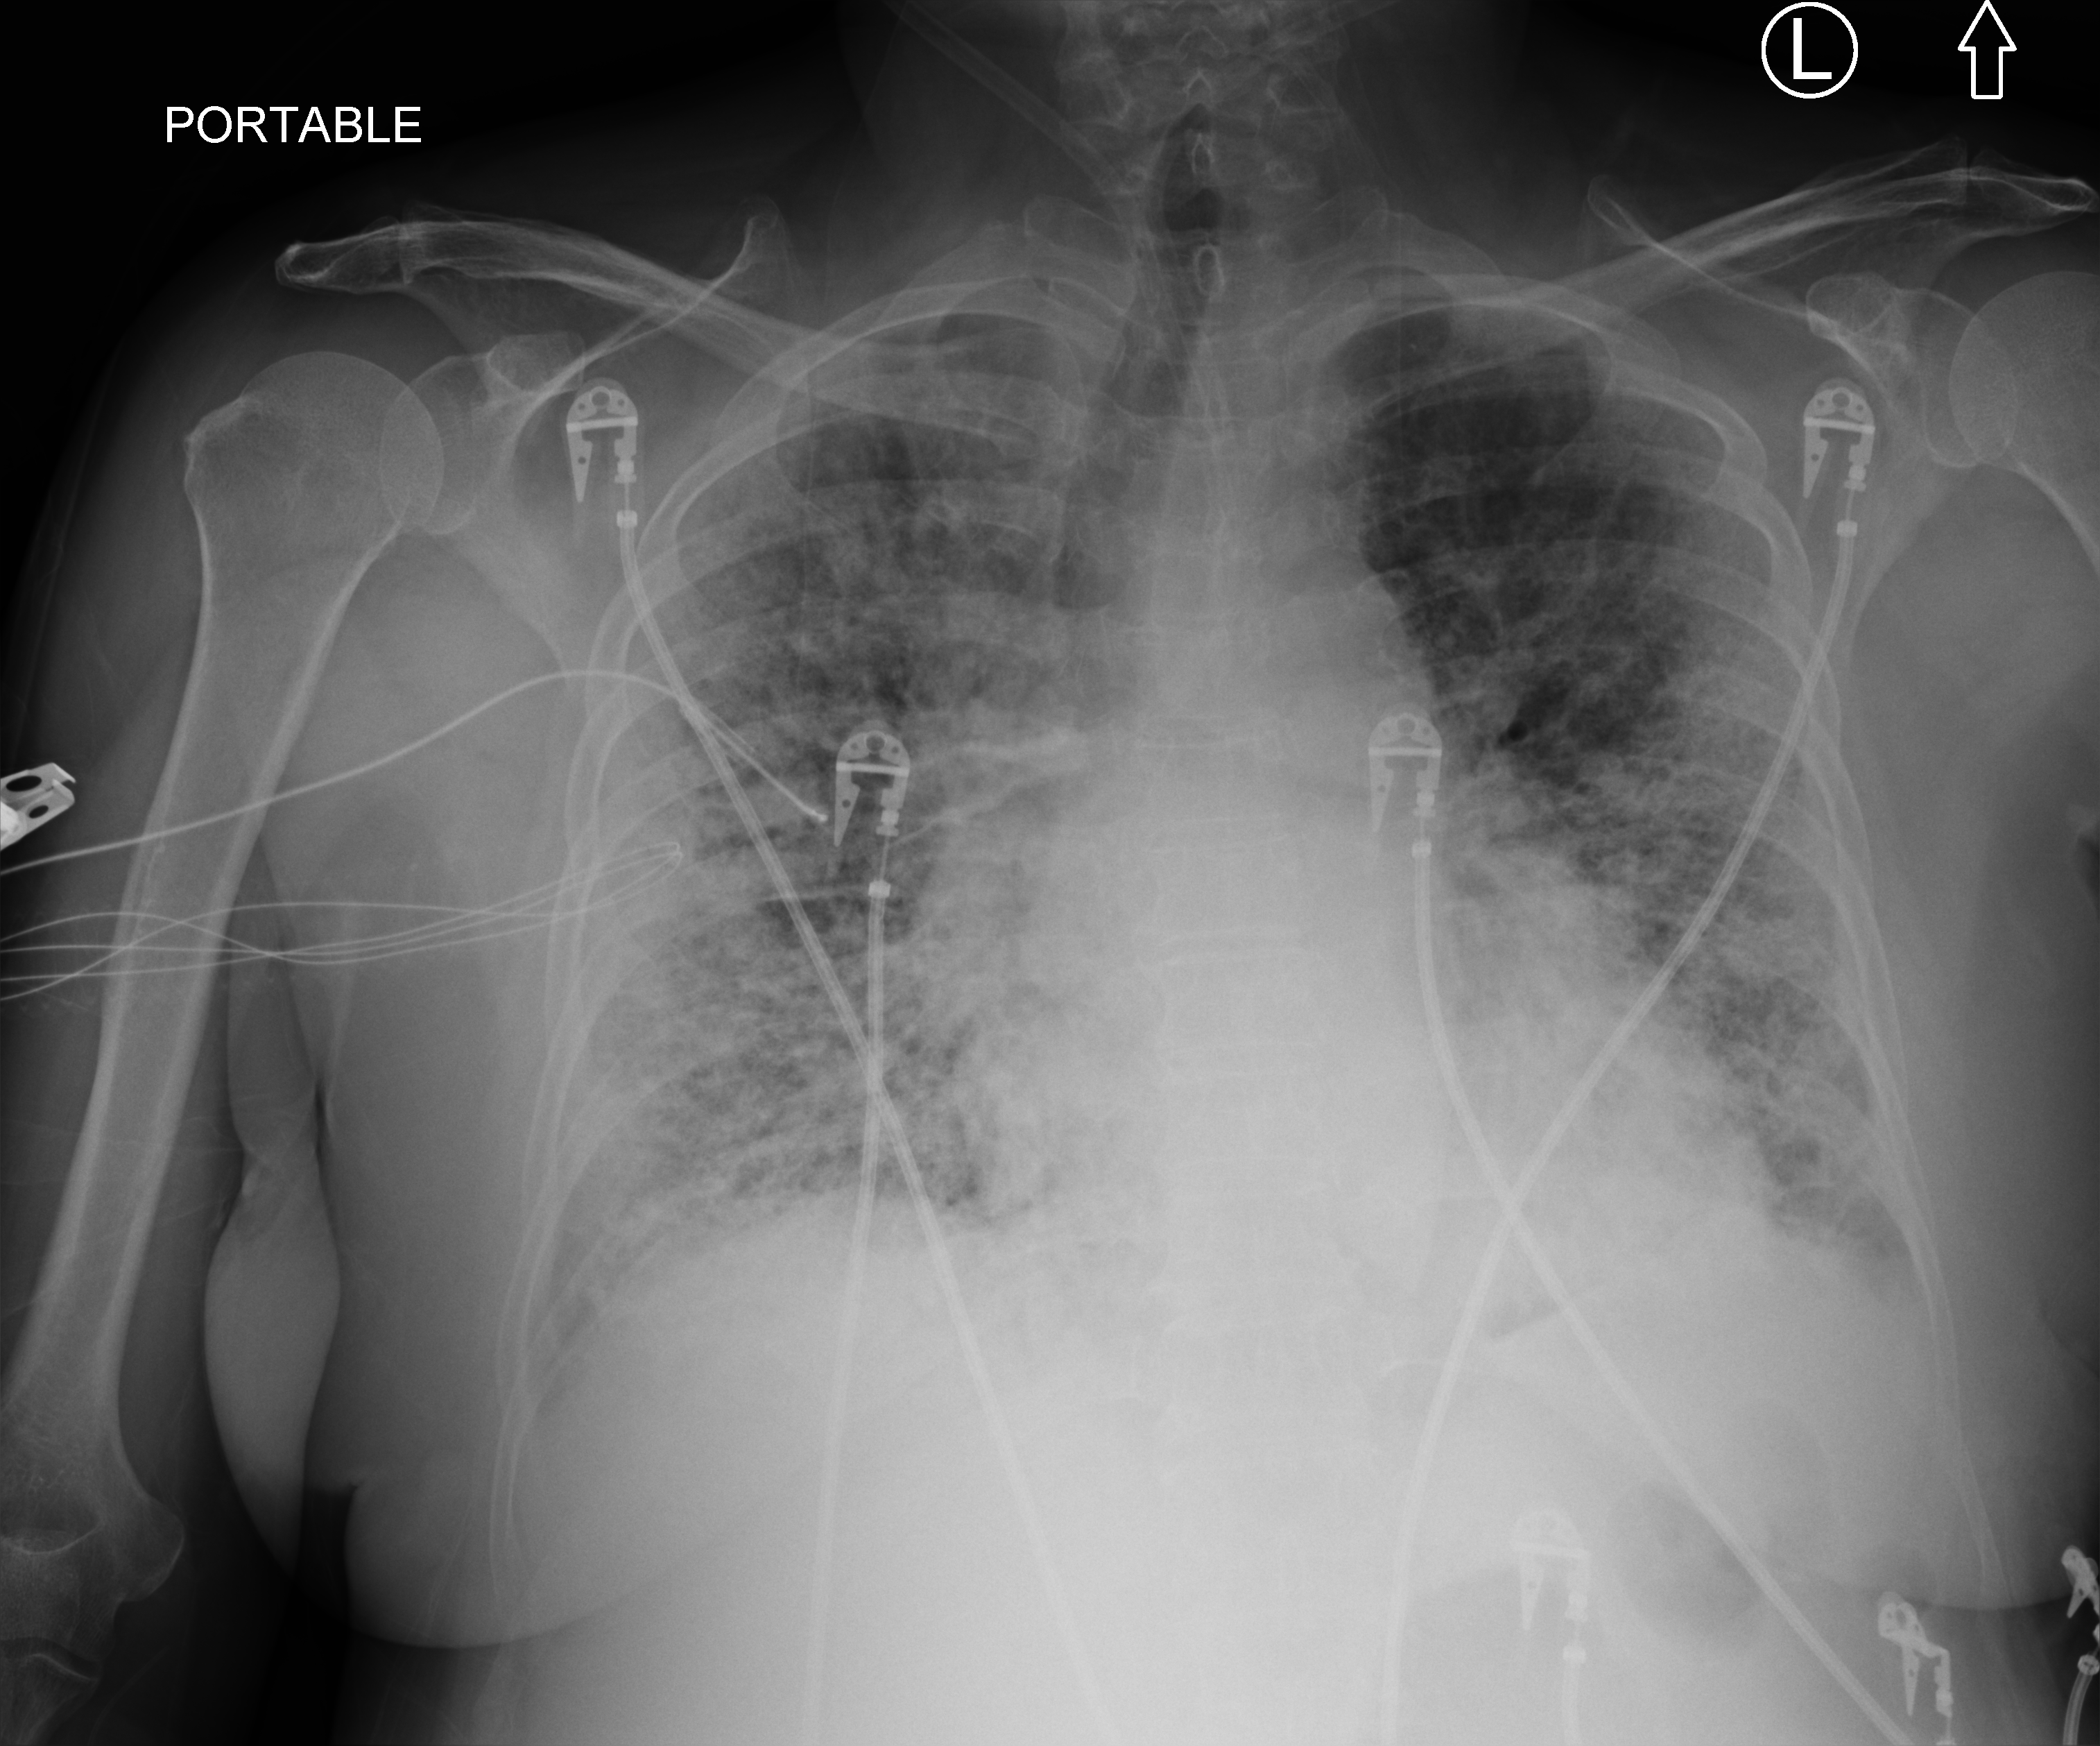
Frontal chest film.
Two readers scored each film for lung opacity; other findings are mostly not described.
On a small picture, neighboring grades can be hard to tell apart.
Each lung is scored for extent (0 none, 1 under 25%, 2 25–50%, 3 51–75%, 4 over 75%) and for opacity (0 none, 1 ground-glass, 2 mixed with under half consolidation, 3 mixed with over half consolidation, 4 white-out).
Reader 1: extent right 4, left 3 (total 7); opacity right 3, left 3 (total 6).
Reader 2: extent right 4, left 4 (total 8); opacity right 2, left 2 (total 4).